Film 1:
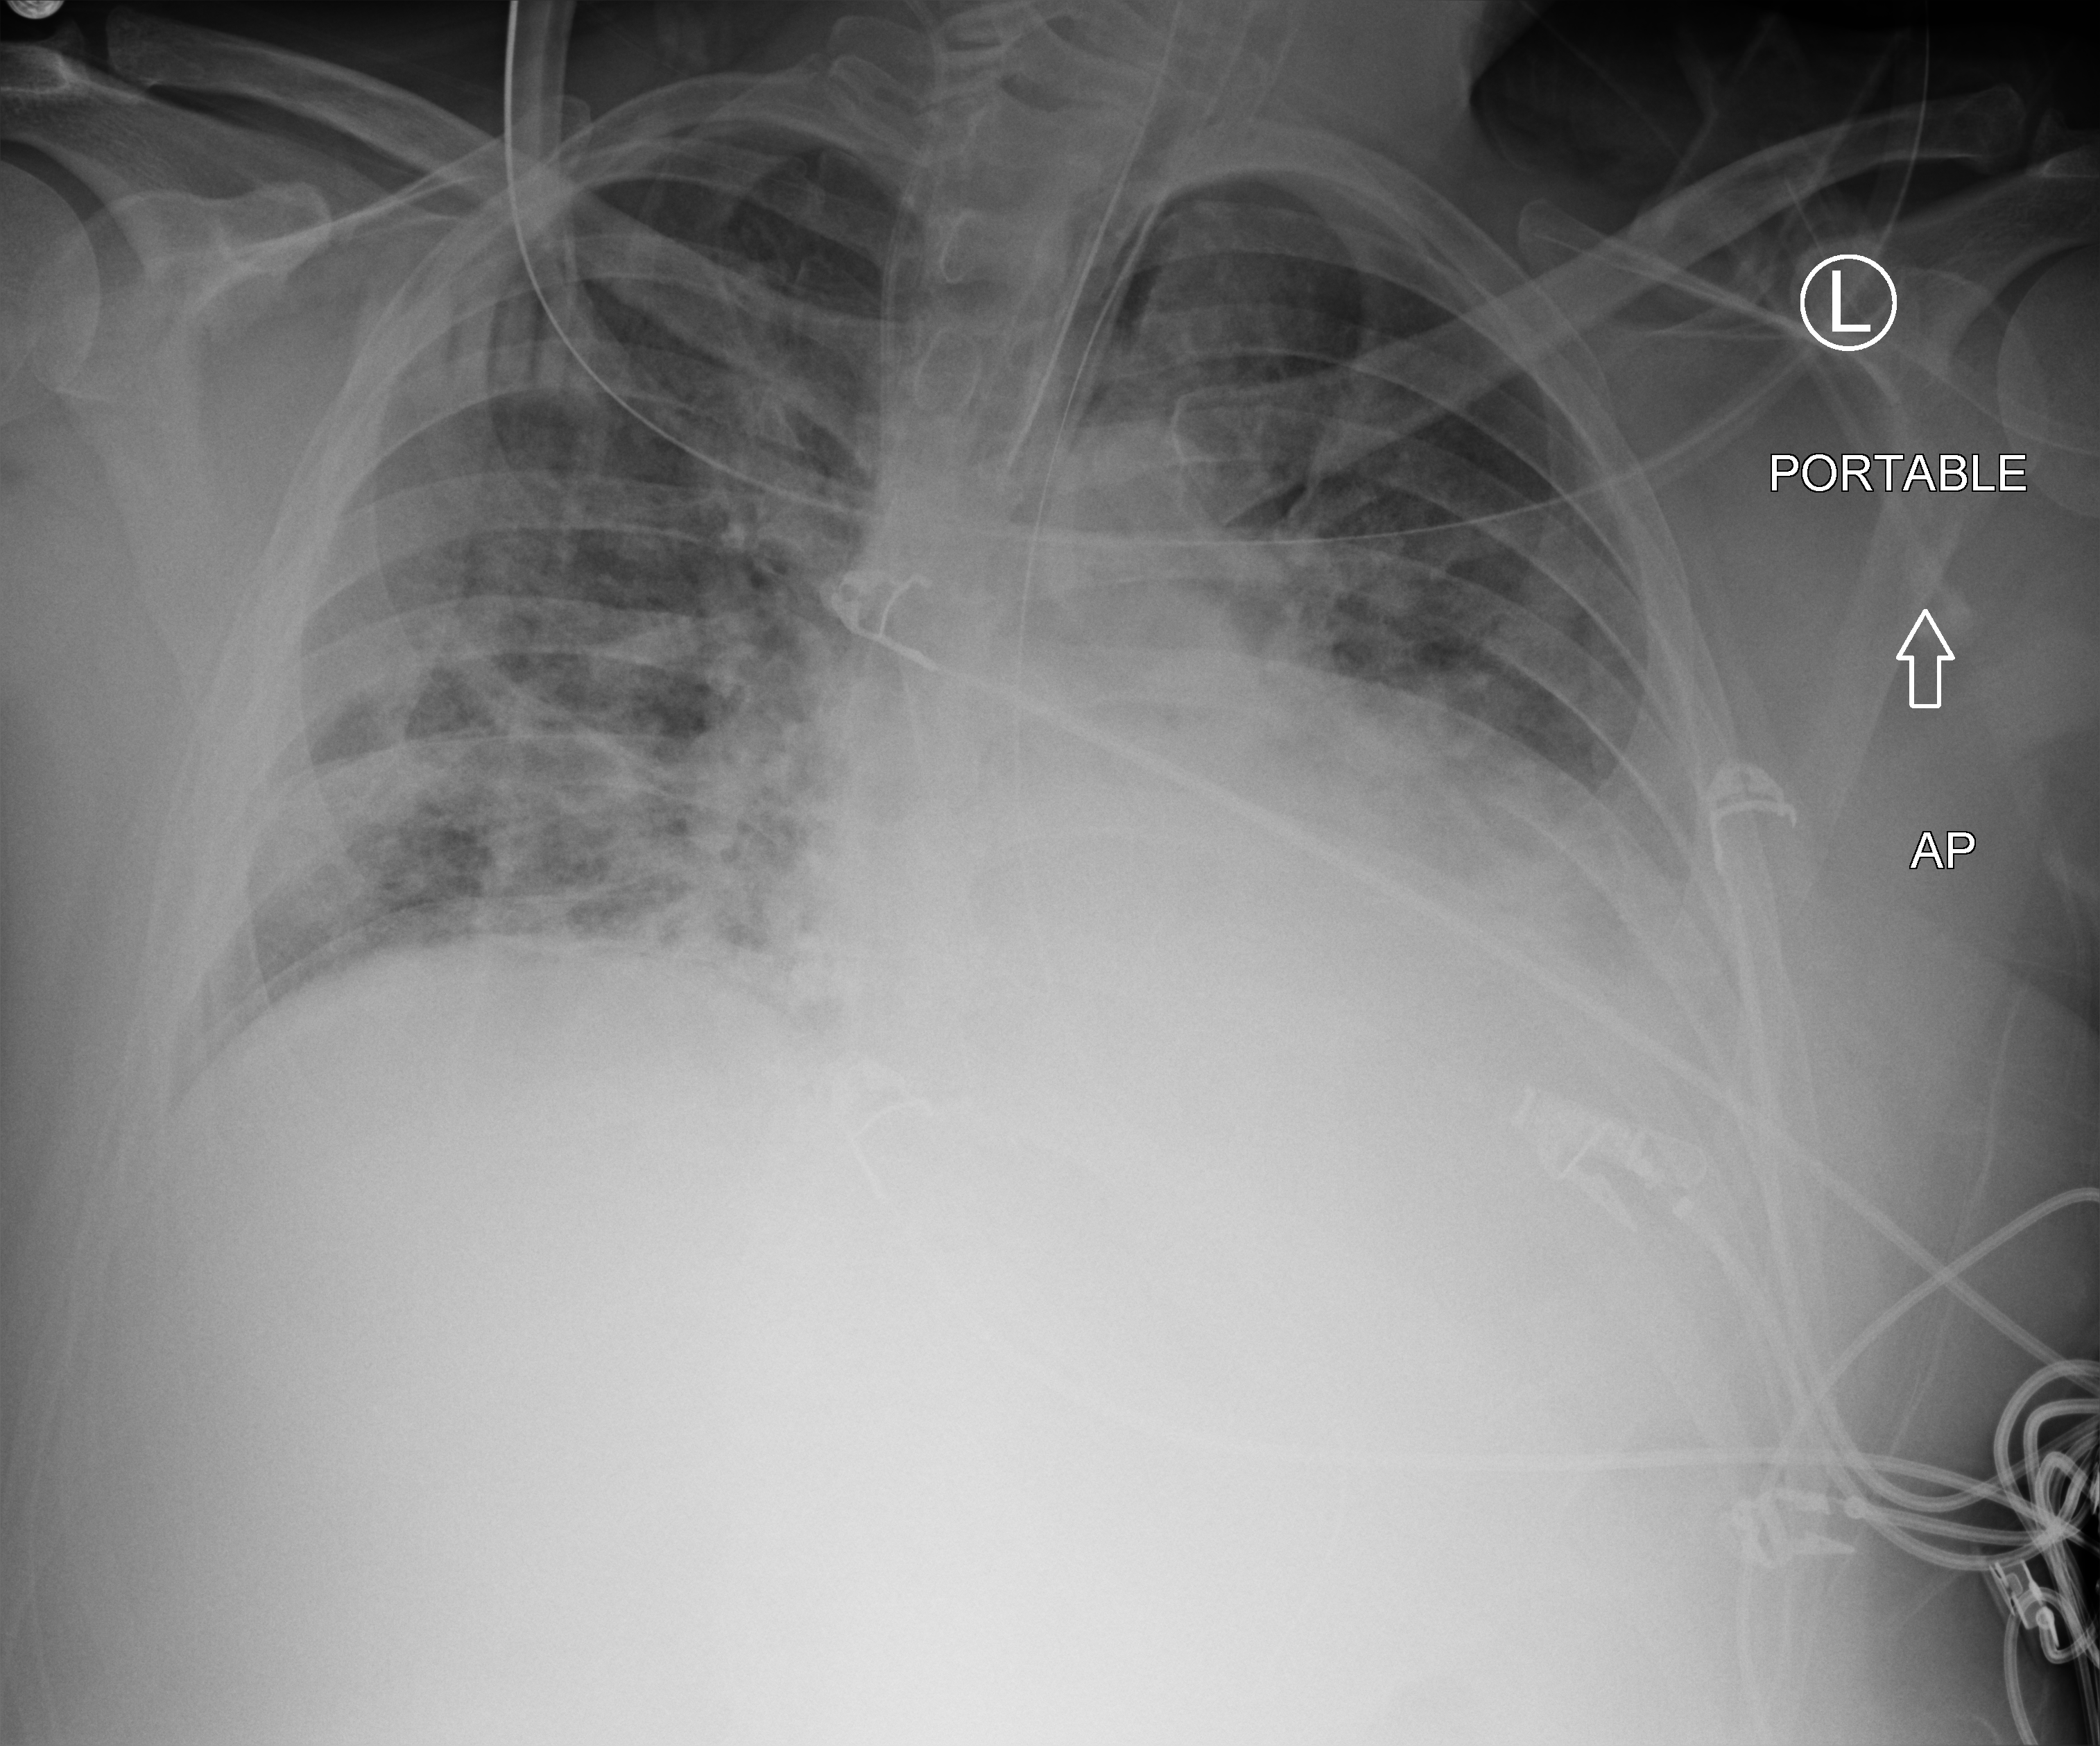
Chest X-ray, frontal view.
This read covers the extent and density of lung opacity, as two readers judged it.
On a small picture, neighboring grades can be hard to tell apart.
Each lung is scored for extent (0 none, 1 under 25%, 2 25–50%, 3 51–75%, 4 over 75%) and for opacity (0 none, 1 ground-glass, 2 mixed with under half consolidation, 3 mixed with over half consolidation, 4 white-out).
Reader 1: extent right 3, left 3 (total 6); opacity right 1, left 1 (total 2).
Reader 2: extent right 2, left 3 (total 5); opacity right 2, left 2 (total 4).
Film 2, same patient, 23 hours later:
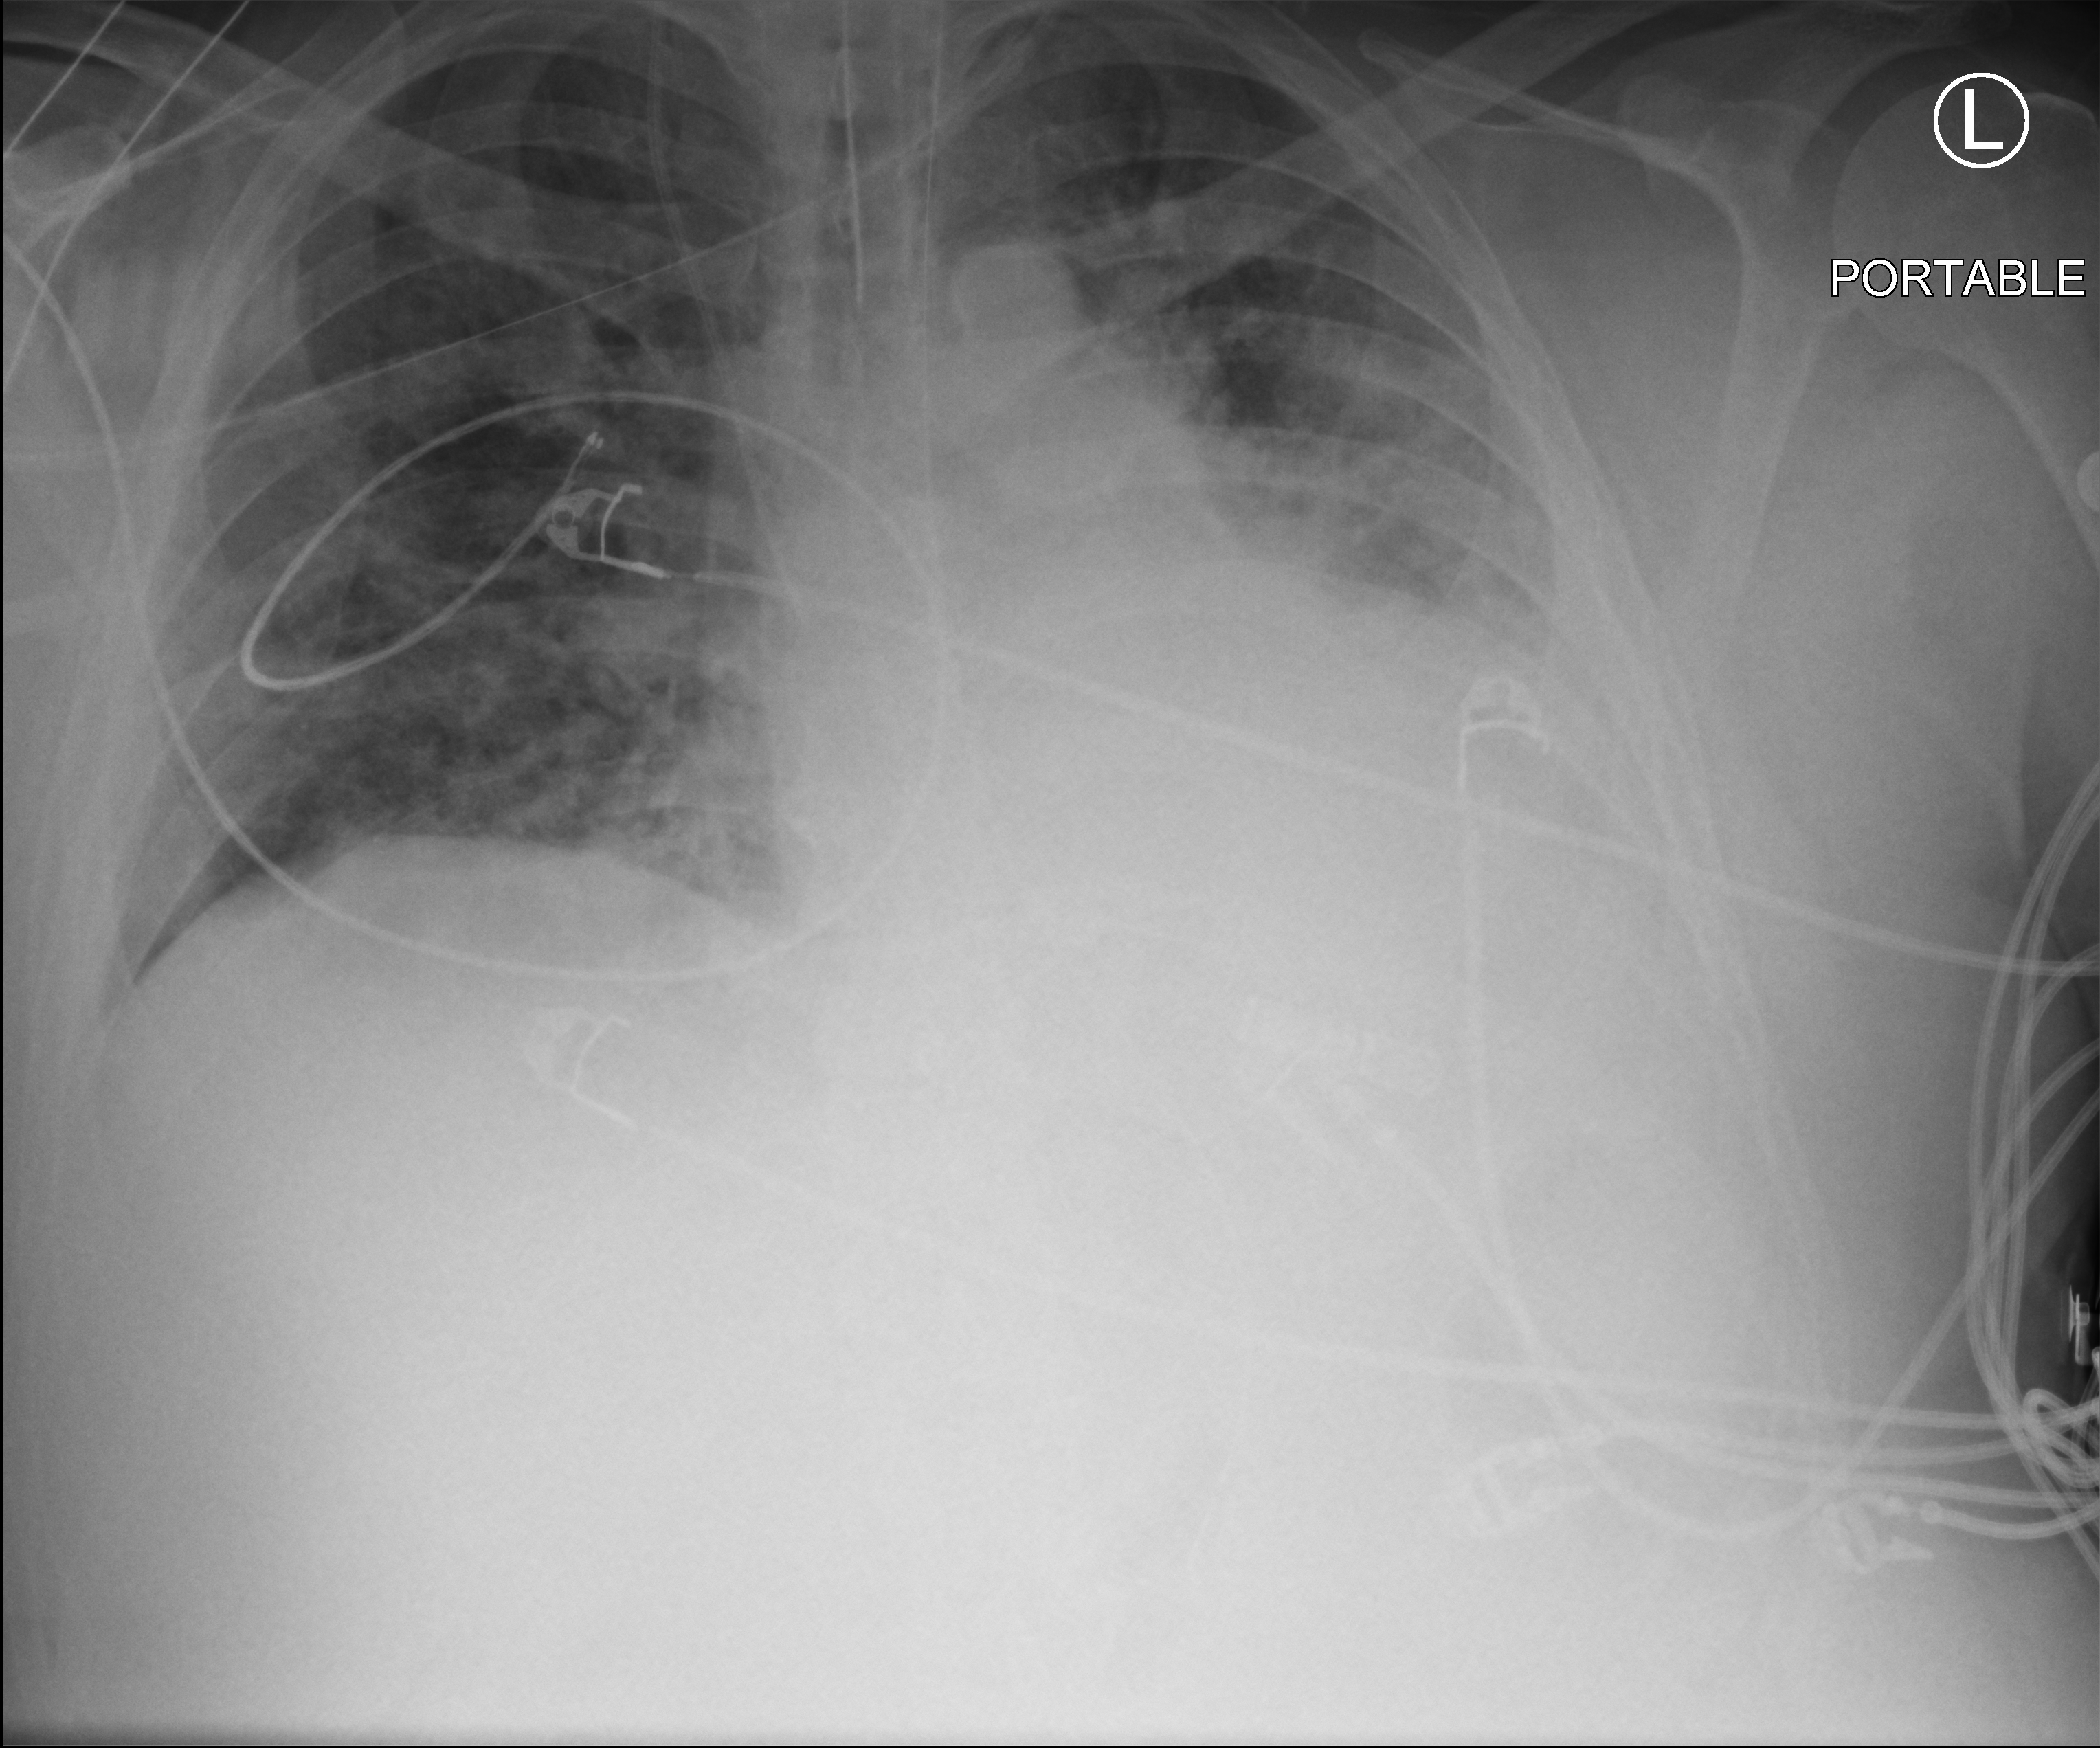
Reader 1: extent right 3, left 3 (total 6); opacity right 1, left 1 (total 2).
Reader 2: extent right 2, left 3 (total 5); opacity right 1, left 2 (total 3).
The first and last films have the same mean total extent, 5.5 of 8.